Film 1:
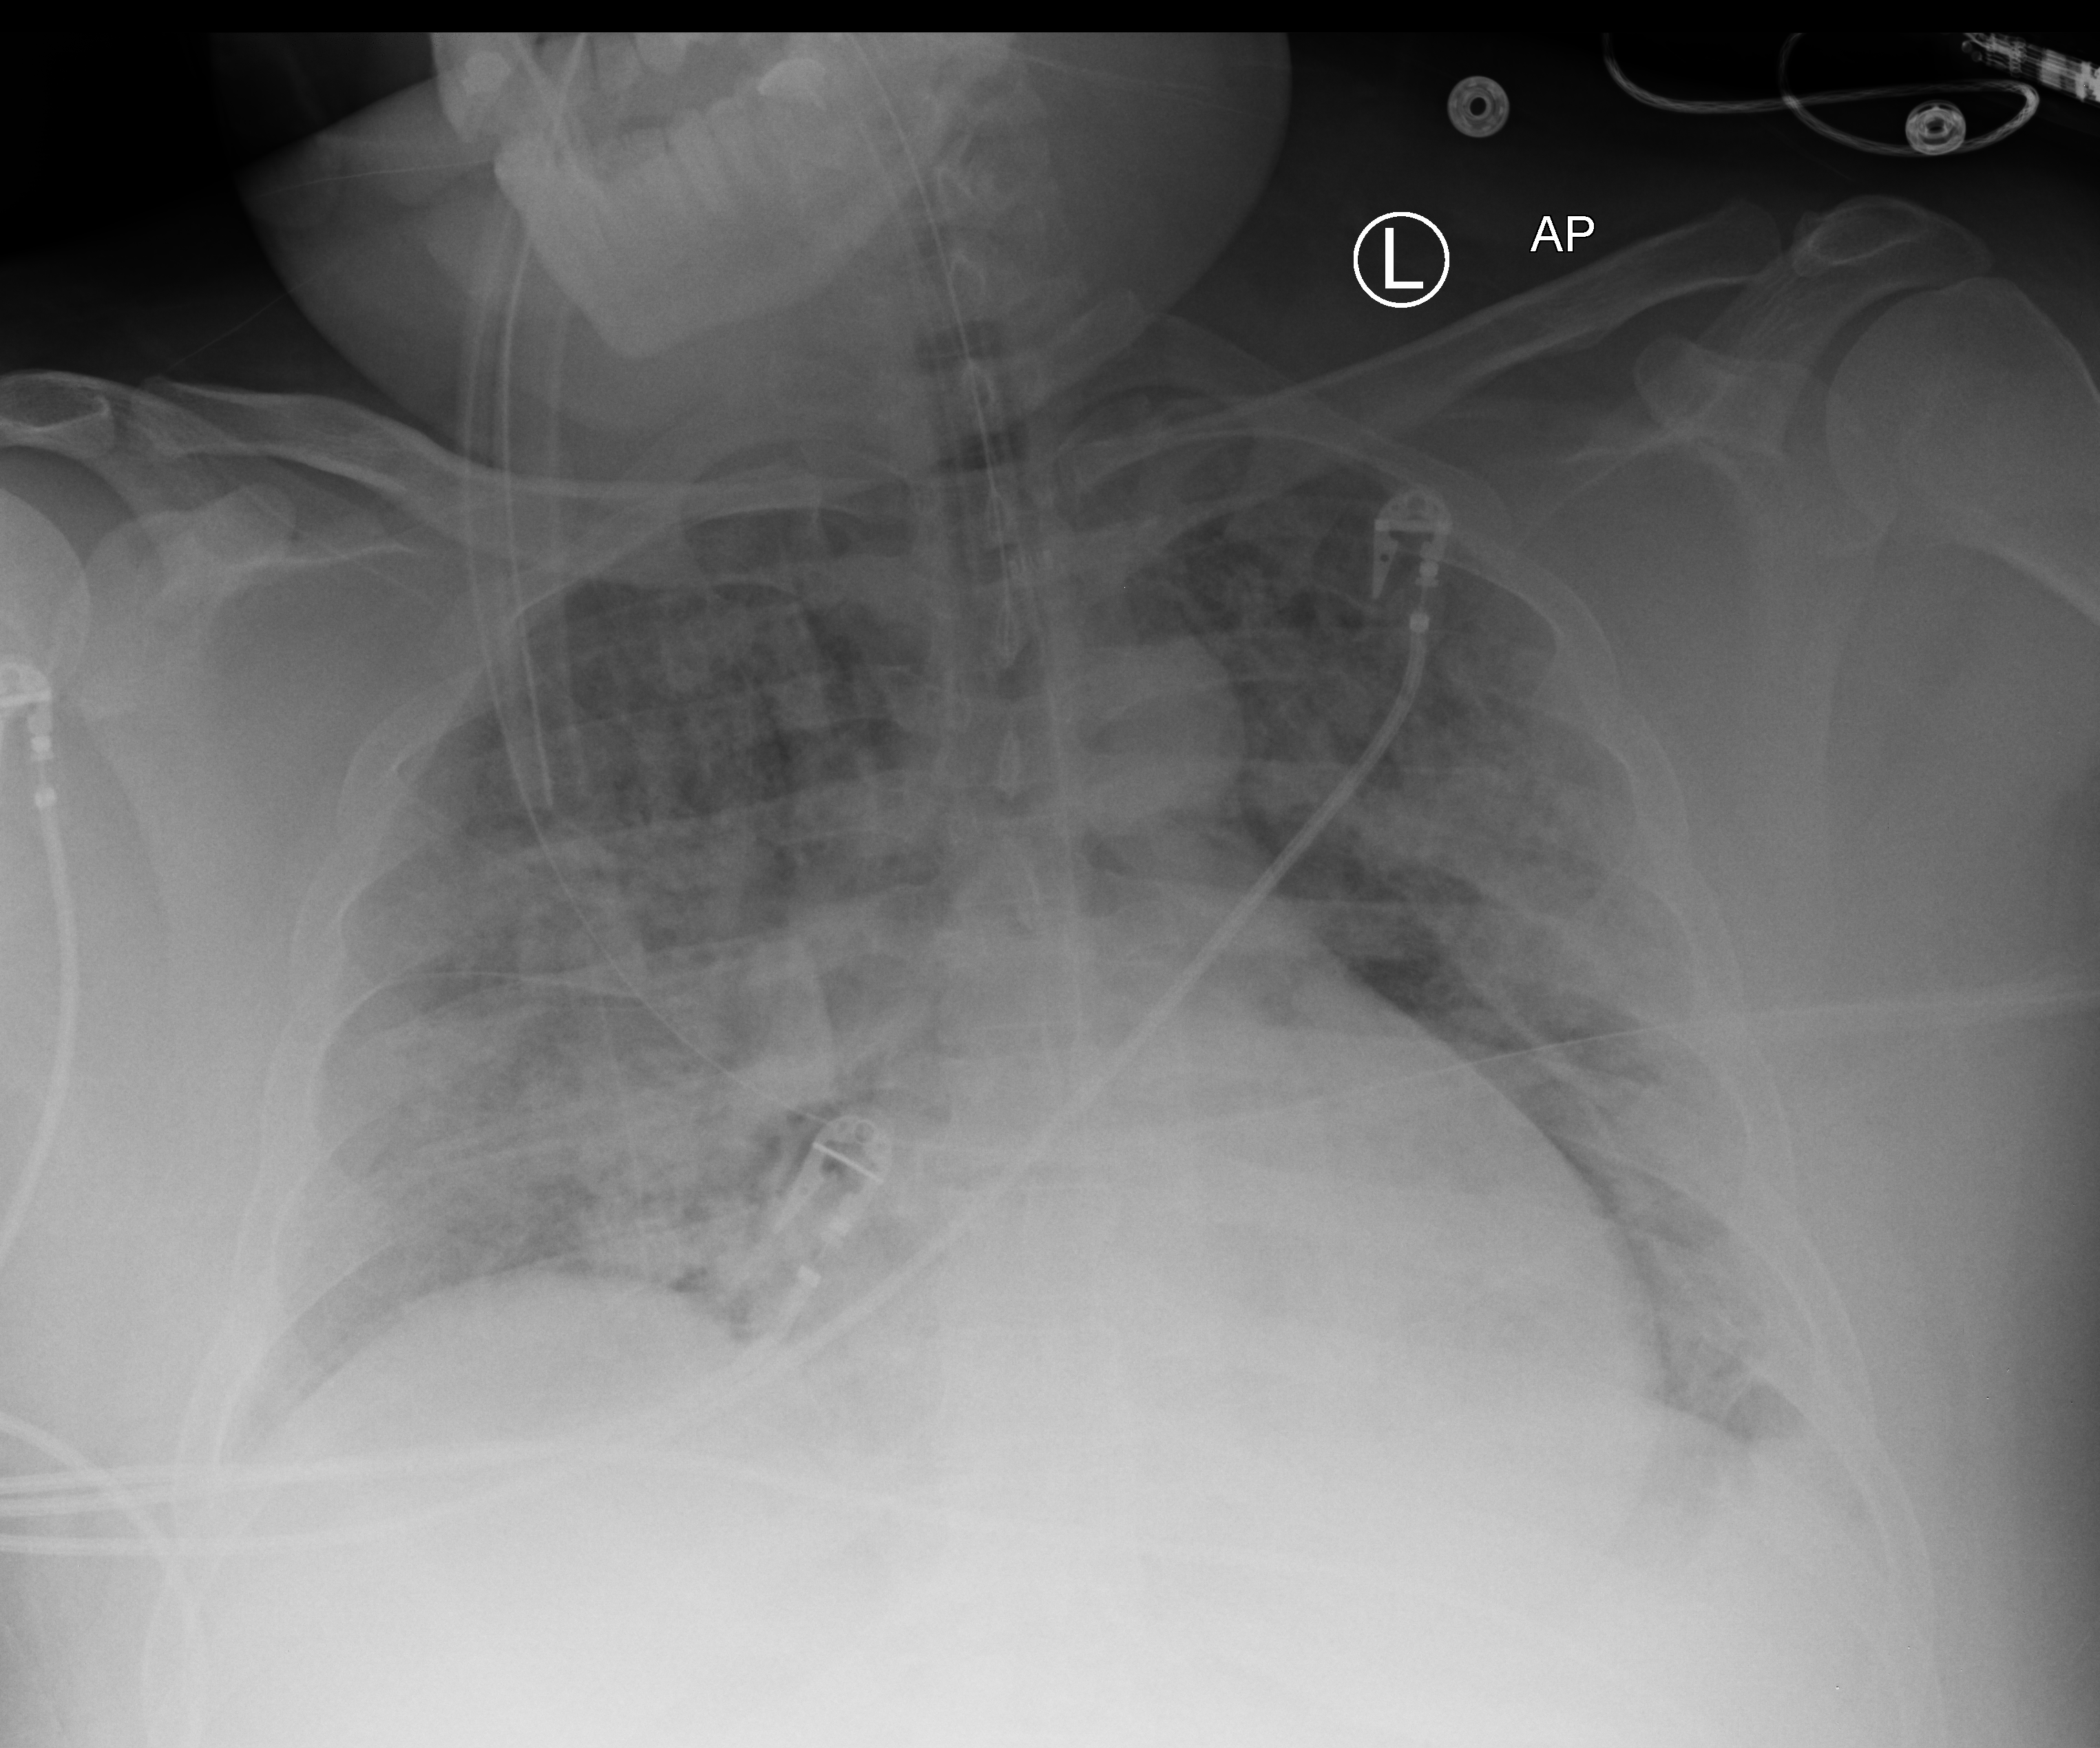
Chest X-ray, frontal view.
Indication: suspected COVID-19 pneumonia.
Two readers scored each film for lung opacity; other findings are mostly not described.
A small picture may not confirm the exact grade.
Right lung: one reader saw mixed opacity, mostly consolidation, involving over 75%; the other saw mixed opacity, mostly ground-glass, involving over 75%. Left lung: one reader saw mixed opacity, mostly consolidation, involving over 75%; the other saw mixed opacity, mostly ground-glass, involving over 75%.
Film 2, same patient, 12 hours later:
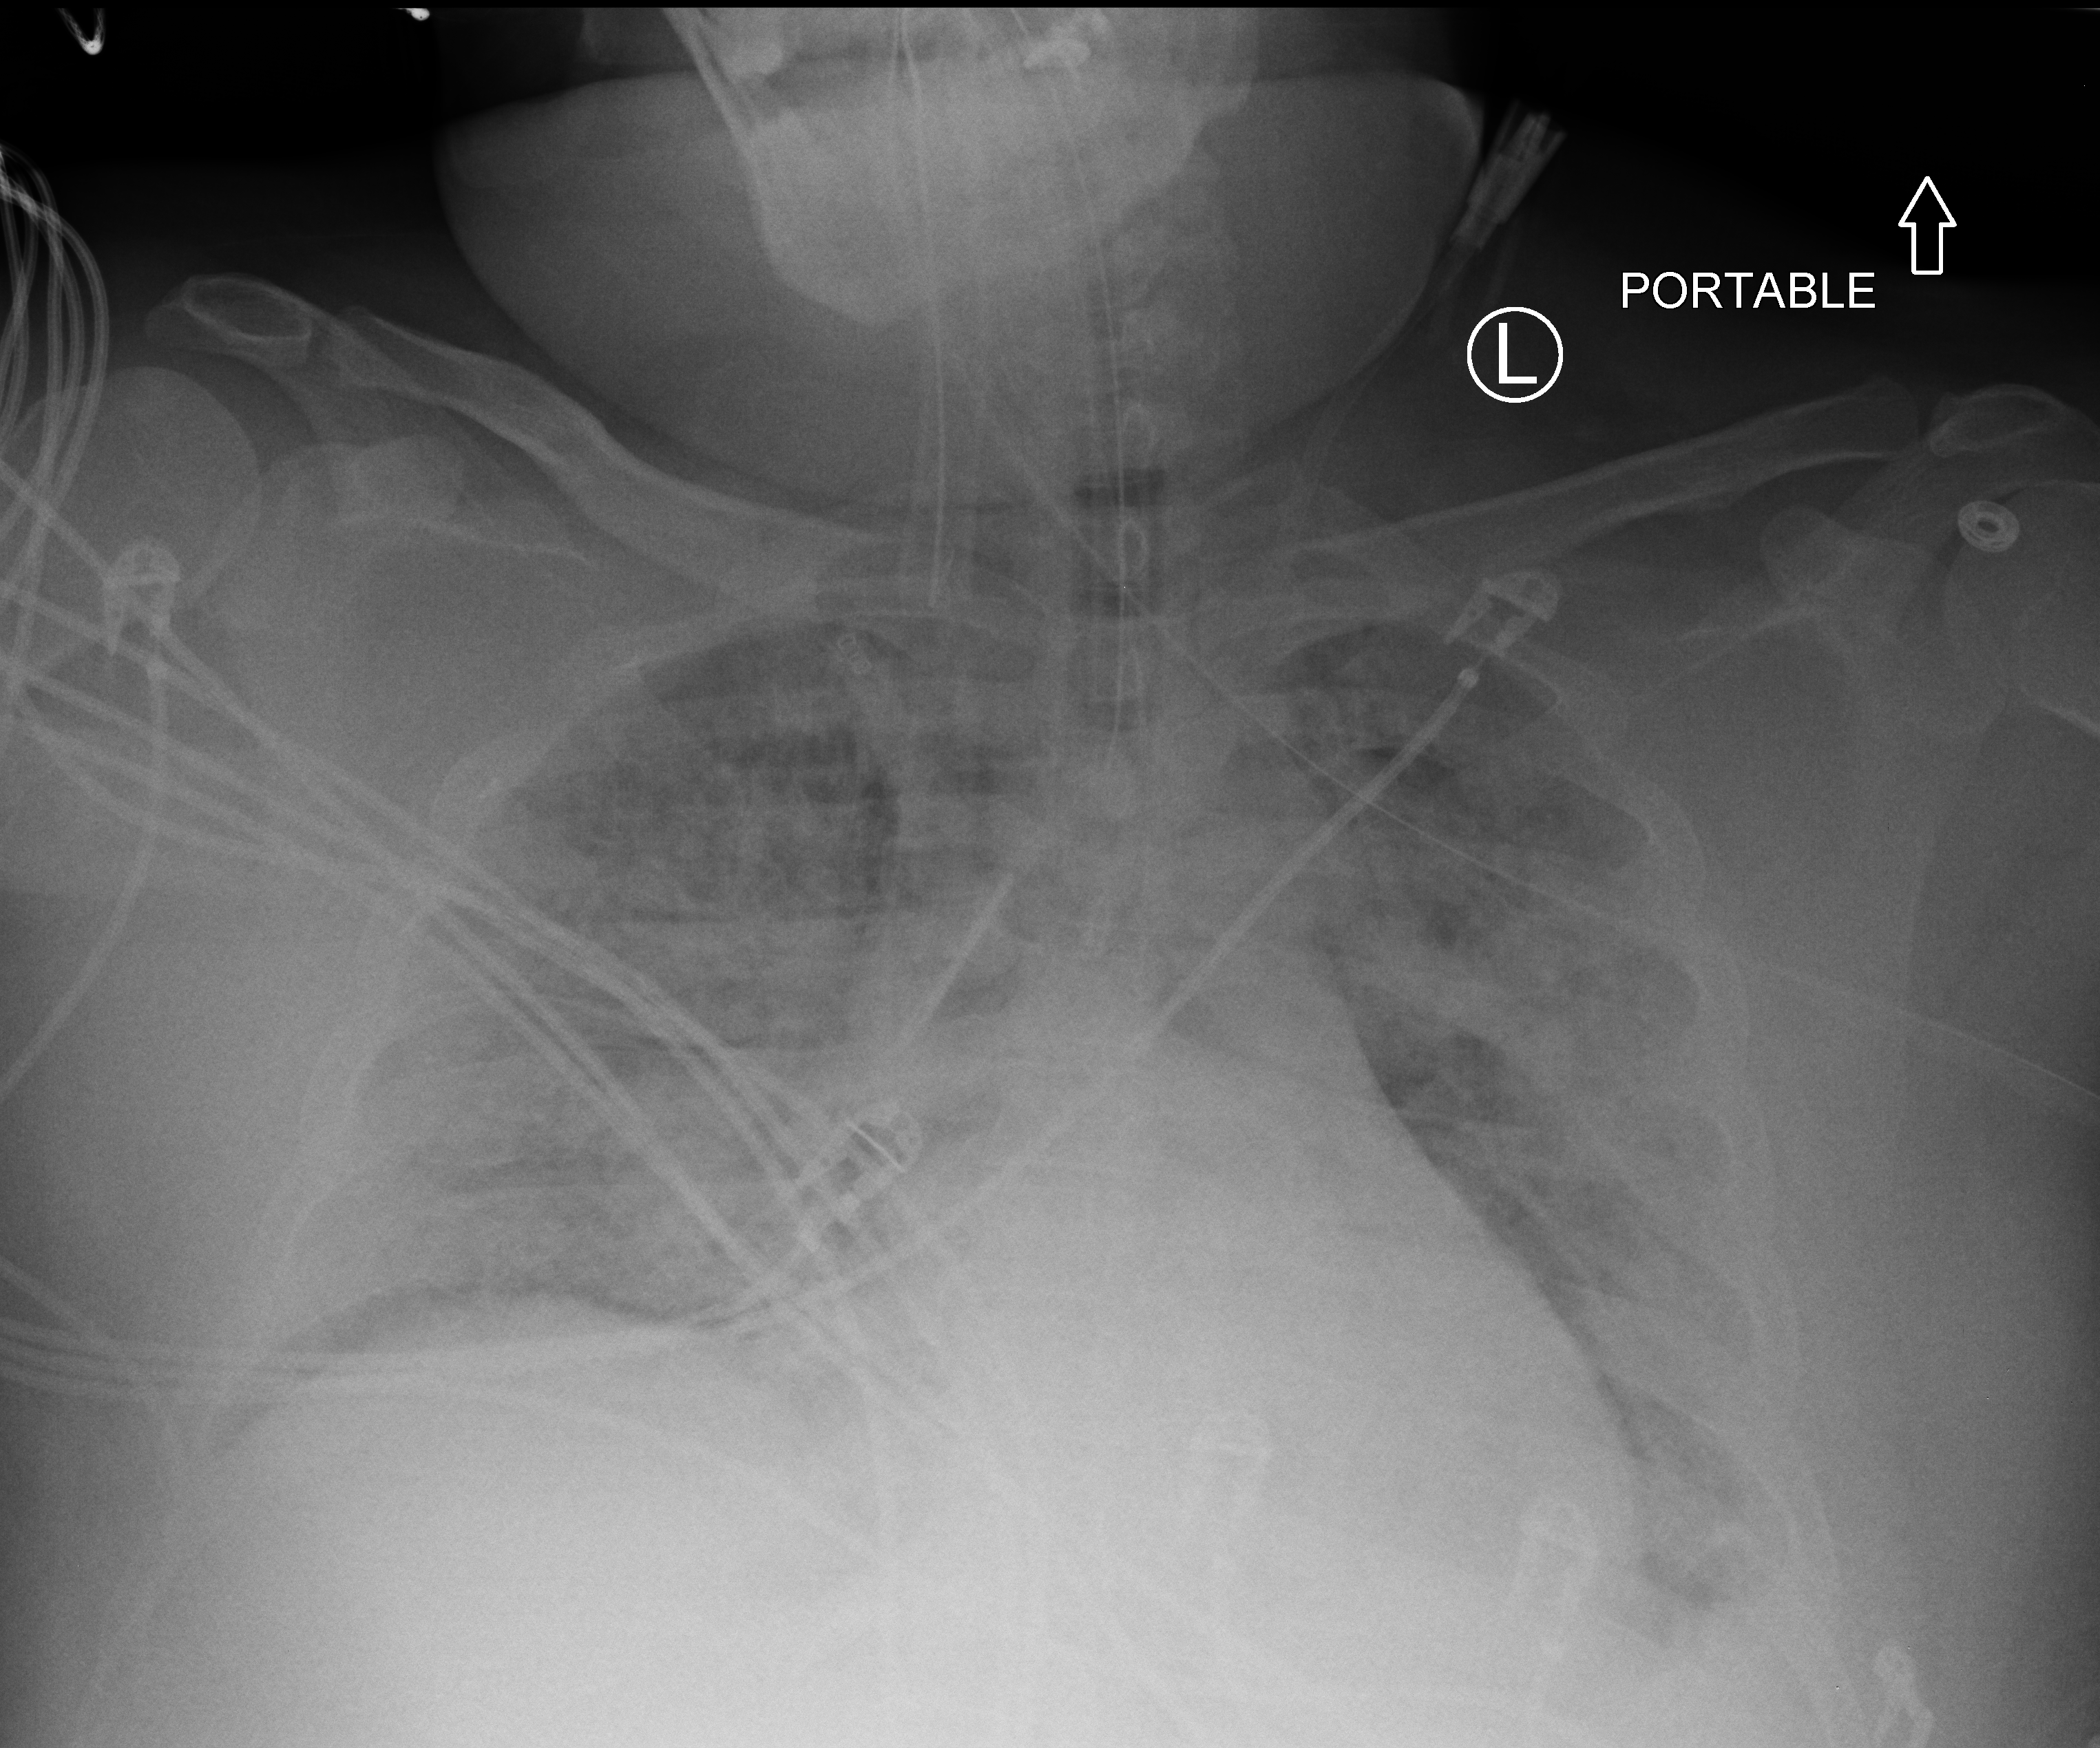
Right lung: the densest grade of opacity (grade 4, white-out), involving over 75%. Left lung: the densest grade of opacity (grade 4, white-out), involving over 75%.
Mean total extent is 8 of 8 on both the first and the last film.